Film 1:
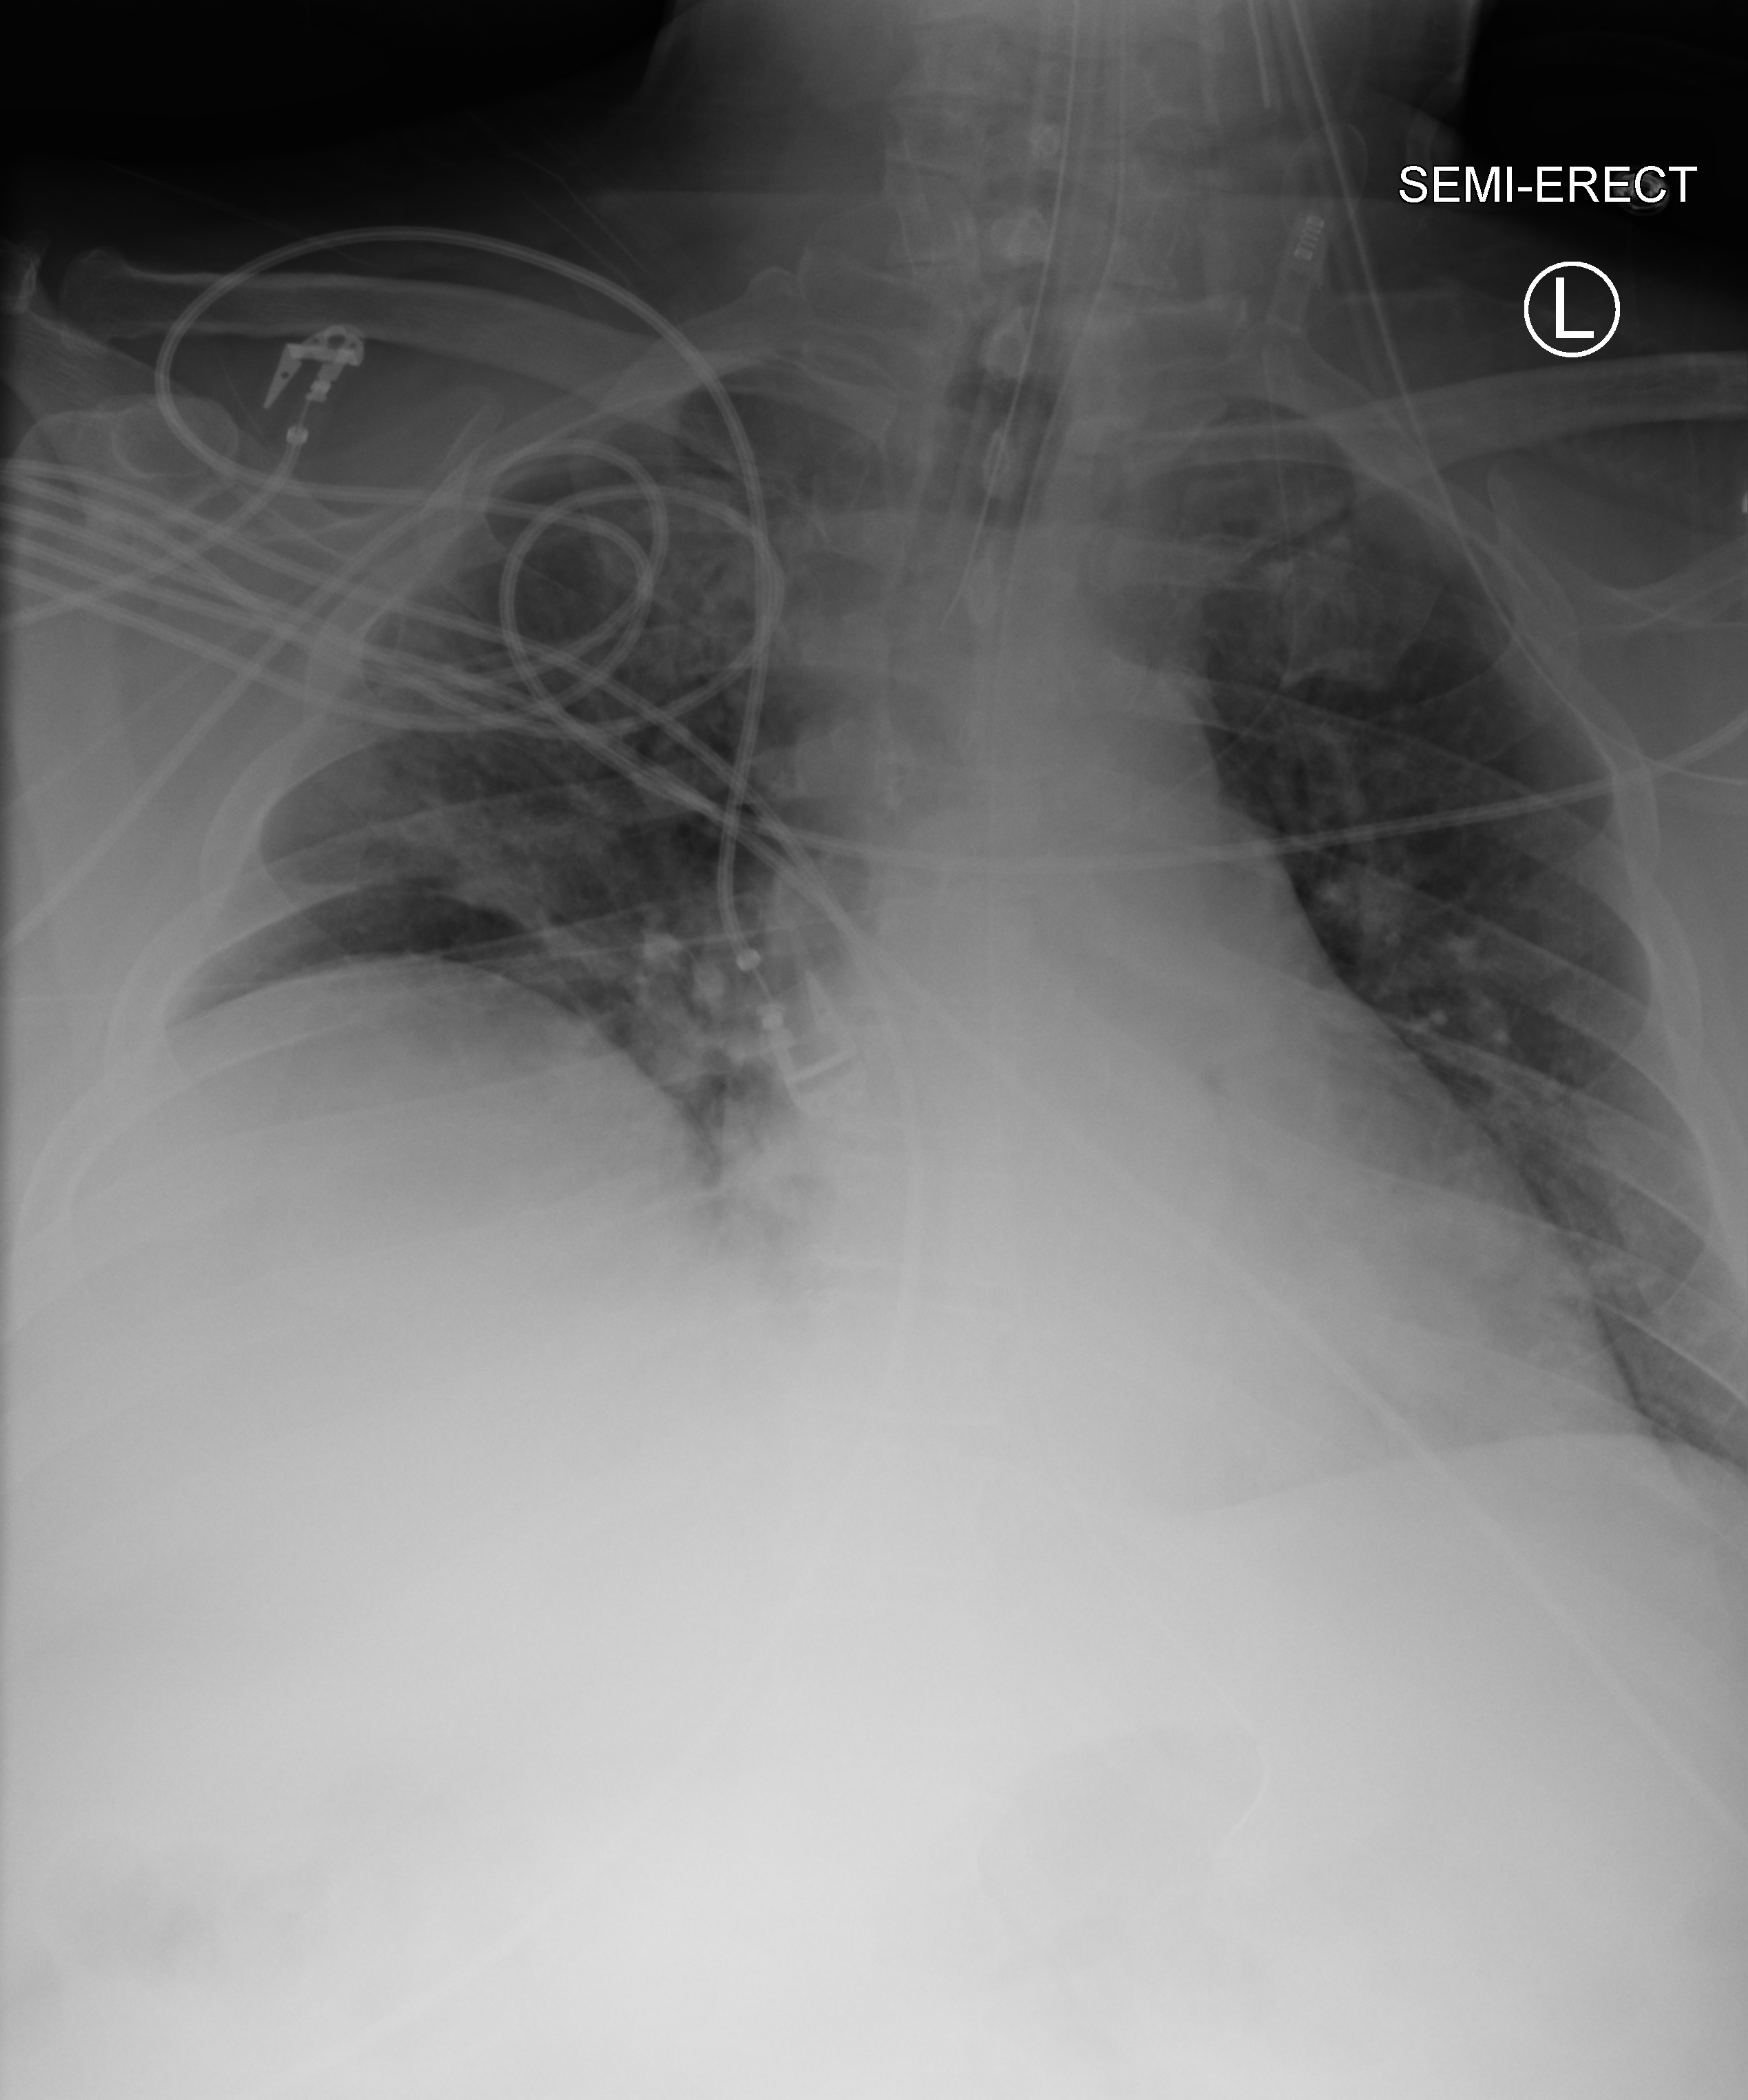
Chest X-ray, frontal view.
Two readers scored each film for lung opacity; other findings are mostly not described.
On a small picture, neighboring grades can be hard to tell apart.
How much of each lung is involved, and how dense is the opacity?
Right lung: ground-glass opacity, involving 25–50%. Left lung: clear to one reader; ground-glass opacity involving 25–50% to the other.
Note: low right lung volume with an elevated hemidiaphragm.
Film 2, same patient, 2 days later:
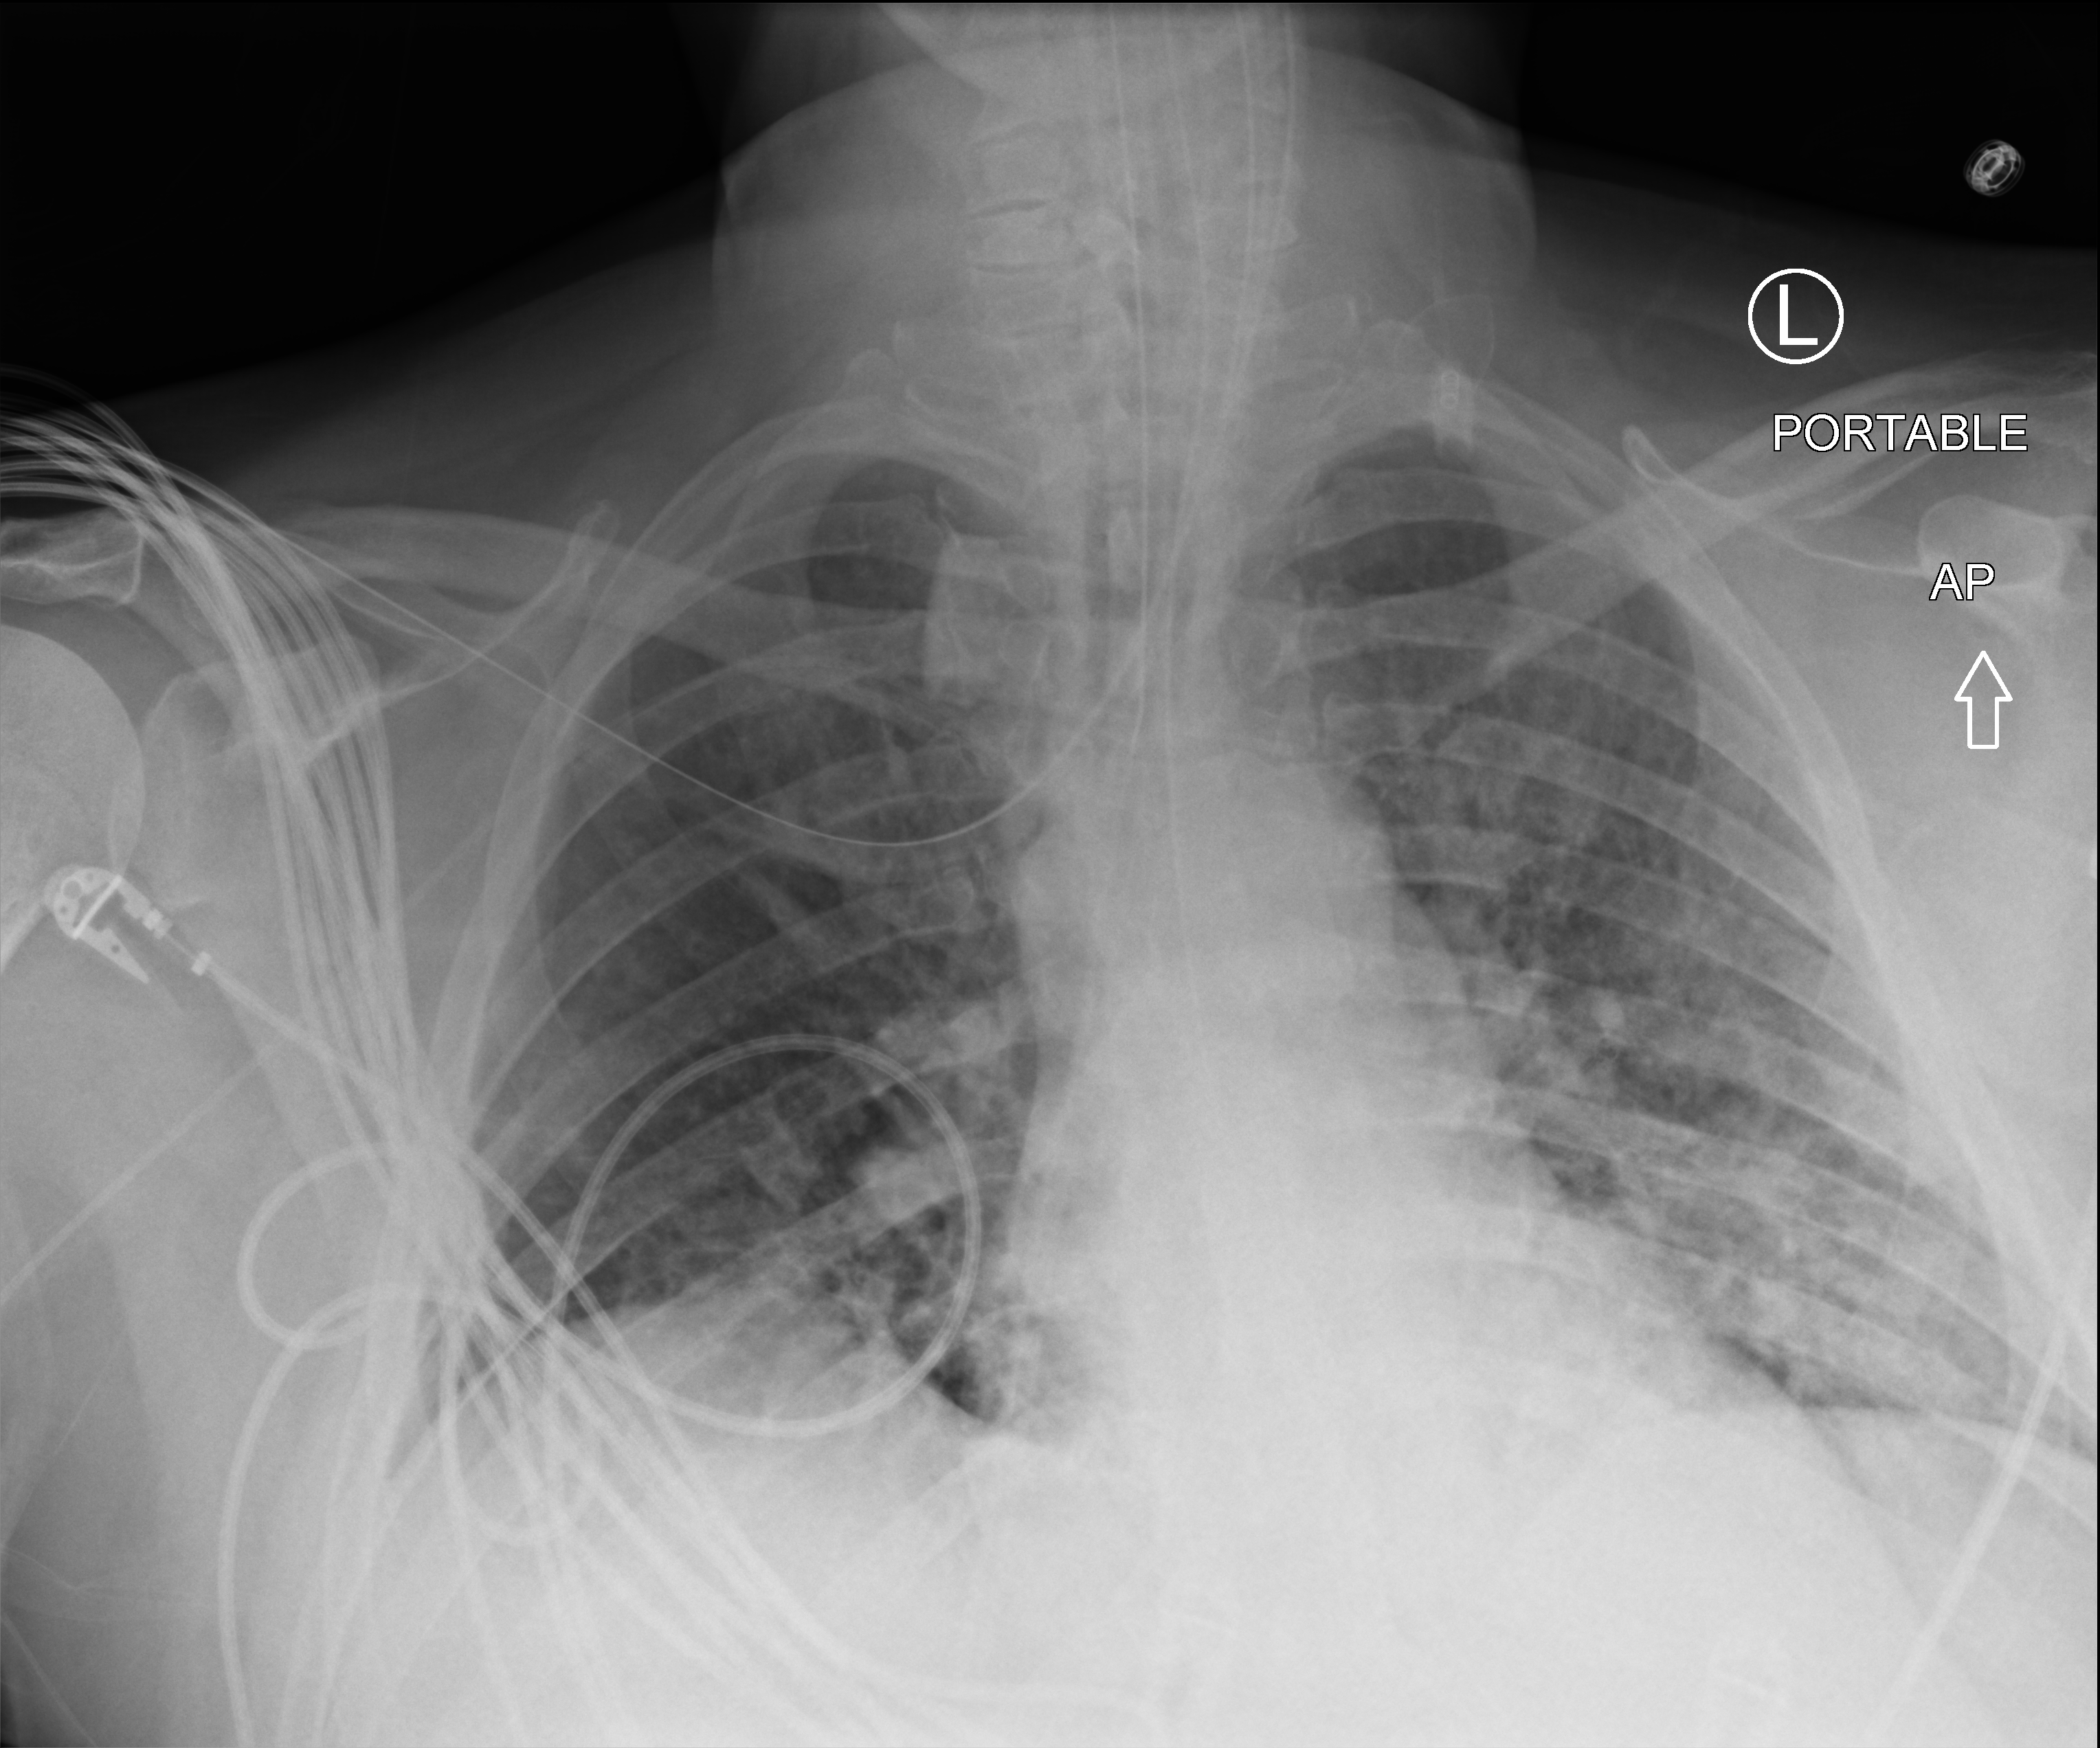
Right lung: ground-glass opacity, involving 25–50%. Left lung: one reader saw ground-glass opacity, involving 25–50%; the other saw mixed opacity, mostly ground-glass, involving 51–75%.
Mean total extent rose from 3 of 8 on the first film to 4.5 on the last.